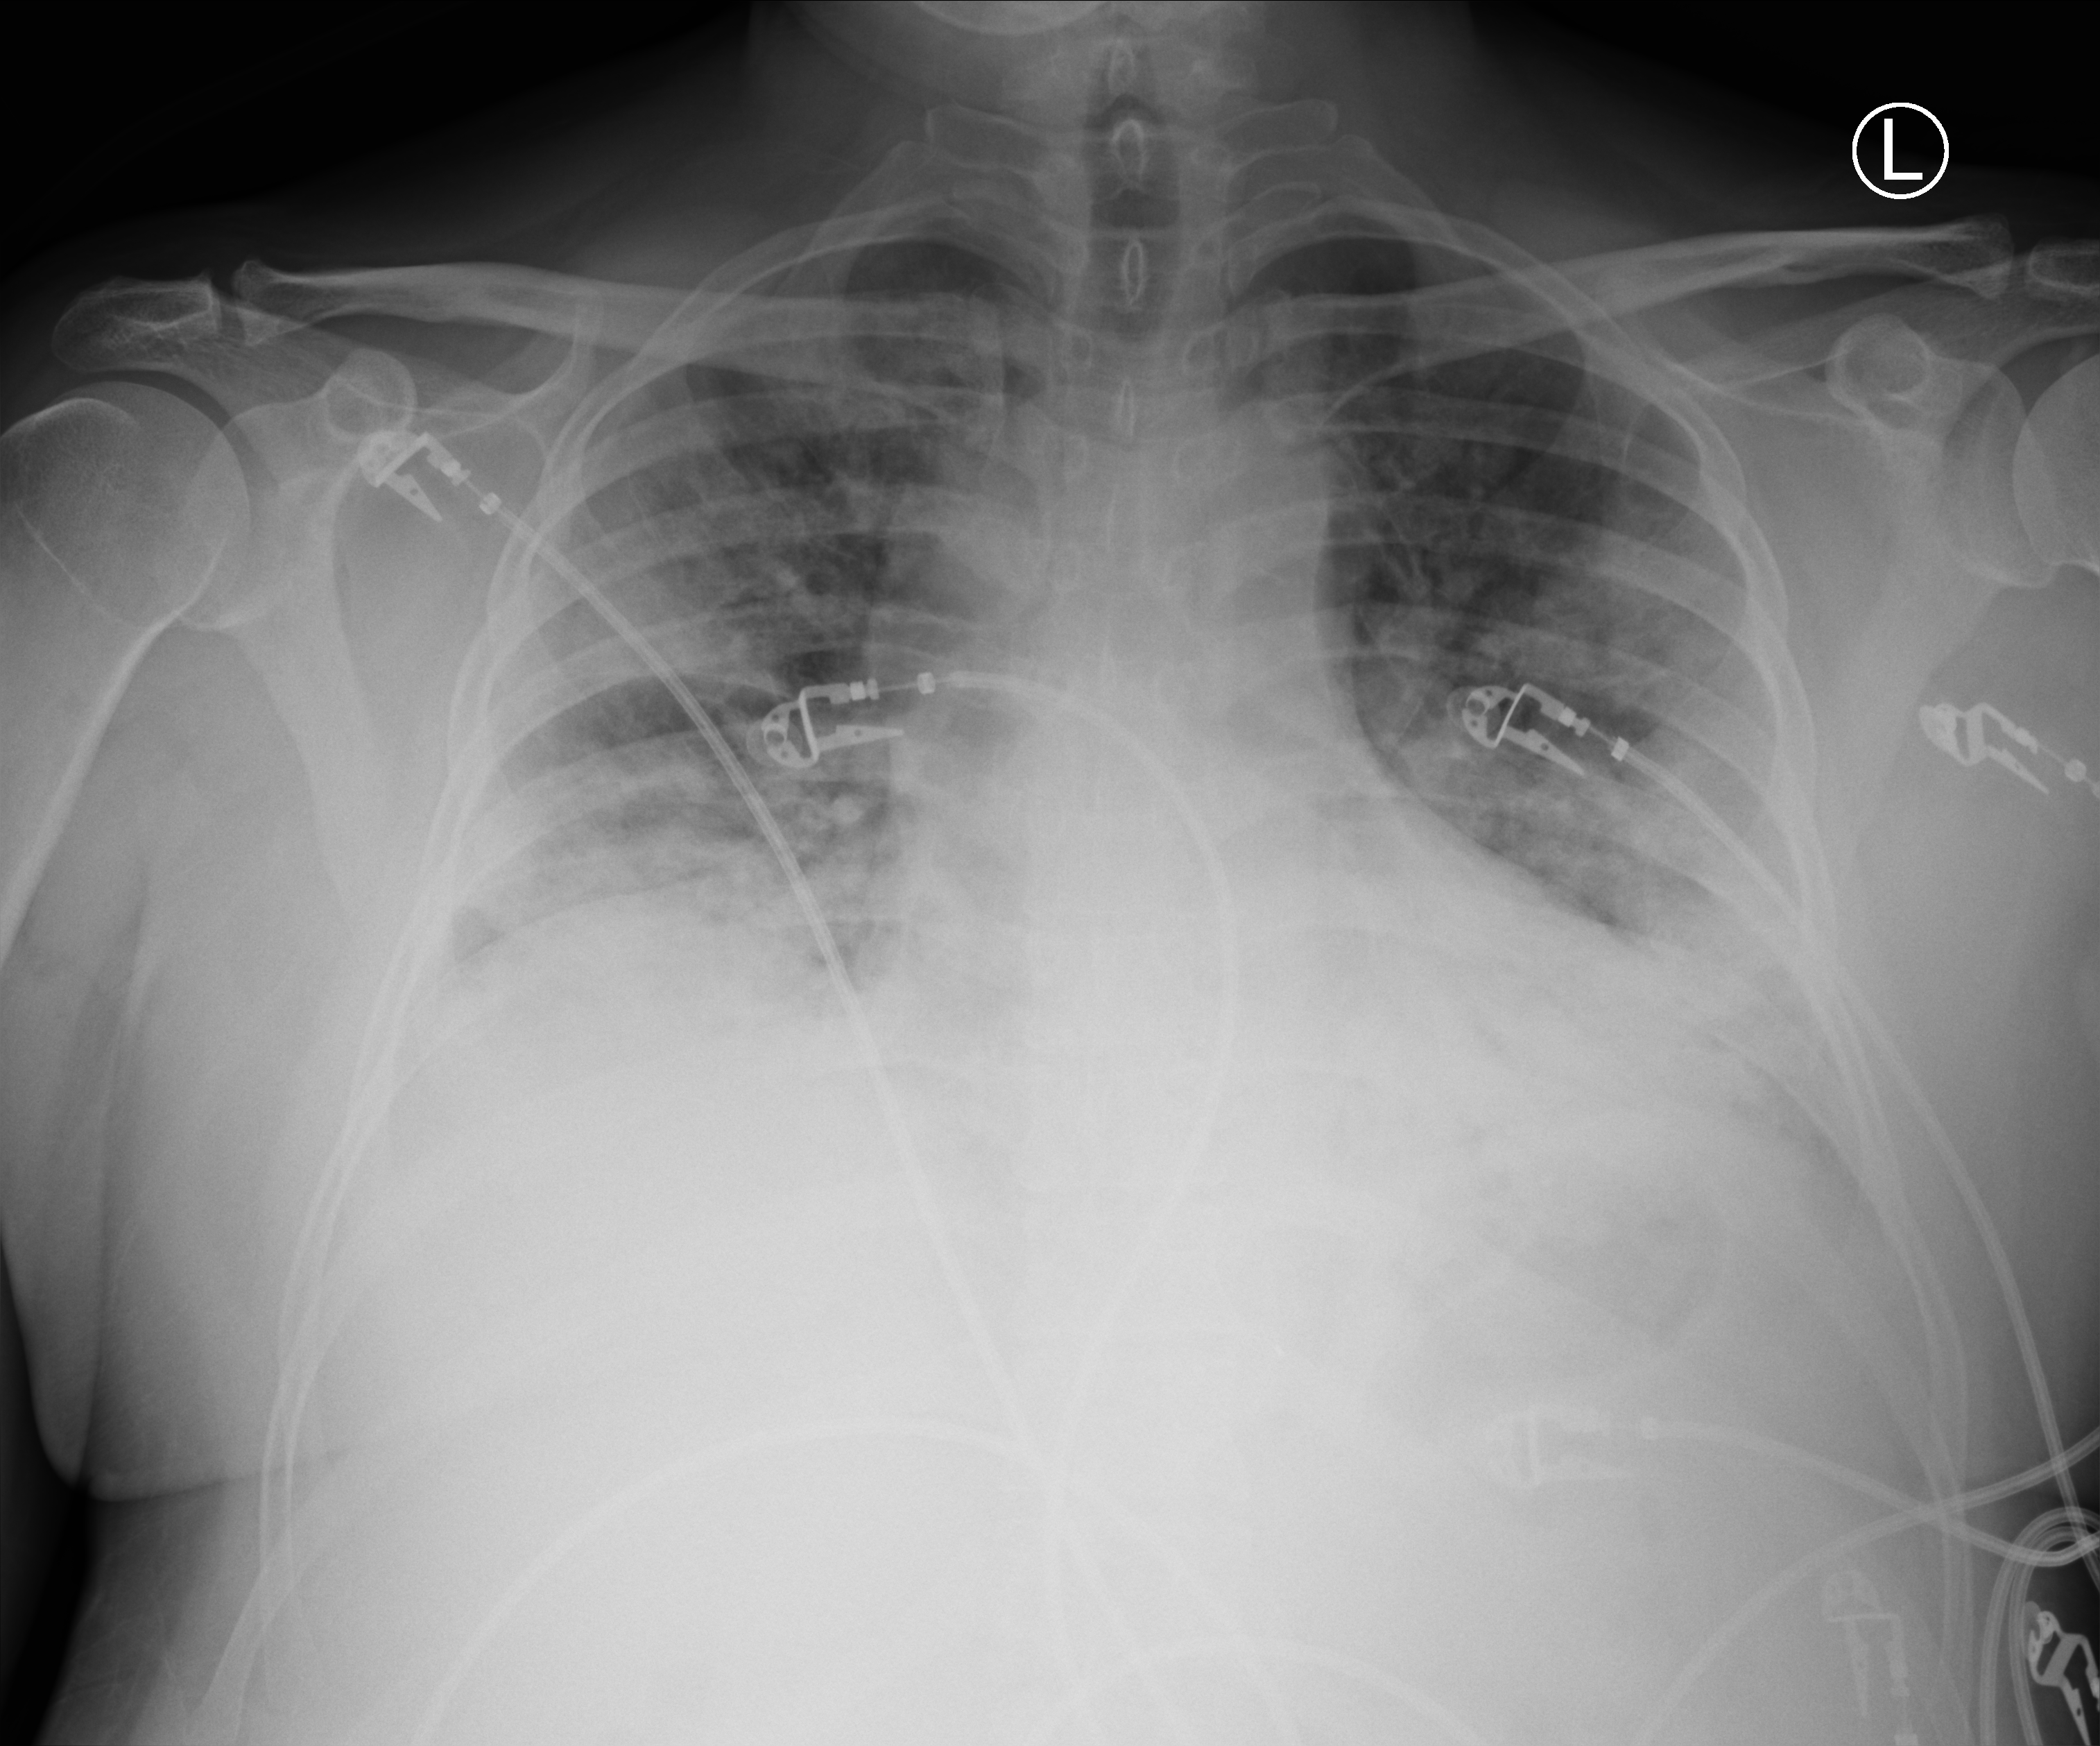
Chest X-ray, frontal view.
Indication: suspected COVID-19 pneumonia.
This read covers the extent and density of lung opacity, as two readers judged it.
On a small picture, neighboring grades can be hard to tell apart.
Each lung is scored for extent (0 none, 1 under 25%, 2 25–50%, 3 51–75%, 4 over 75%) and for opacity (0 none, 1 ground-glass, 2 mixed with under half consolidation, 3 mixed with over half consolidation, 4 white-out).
Reader 1: extent right 3, left 3 (total 6); opacity right 3, left 3 (total 6).
Reader 2: extent right 3, left 3 (total 6); opacity right 3, left 3 (total 6).